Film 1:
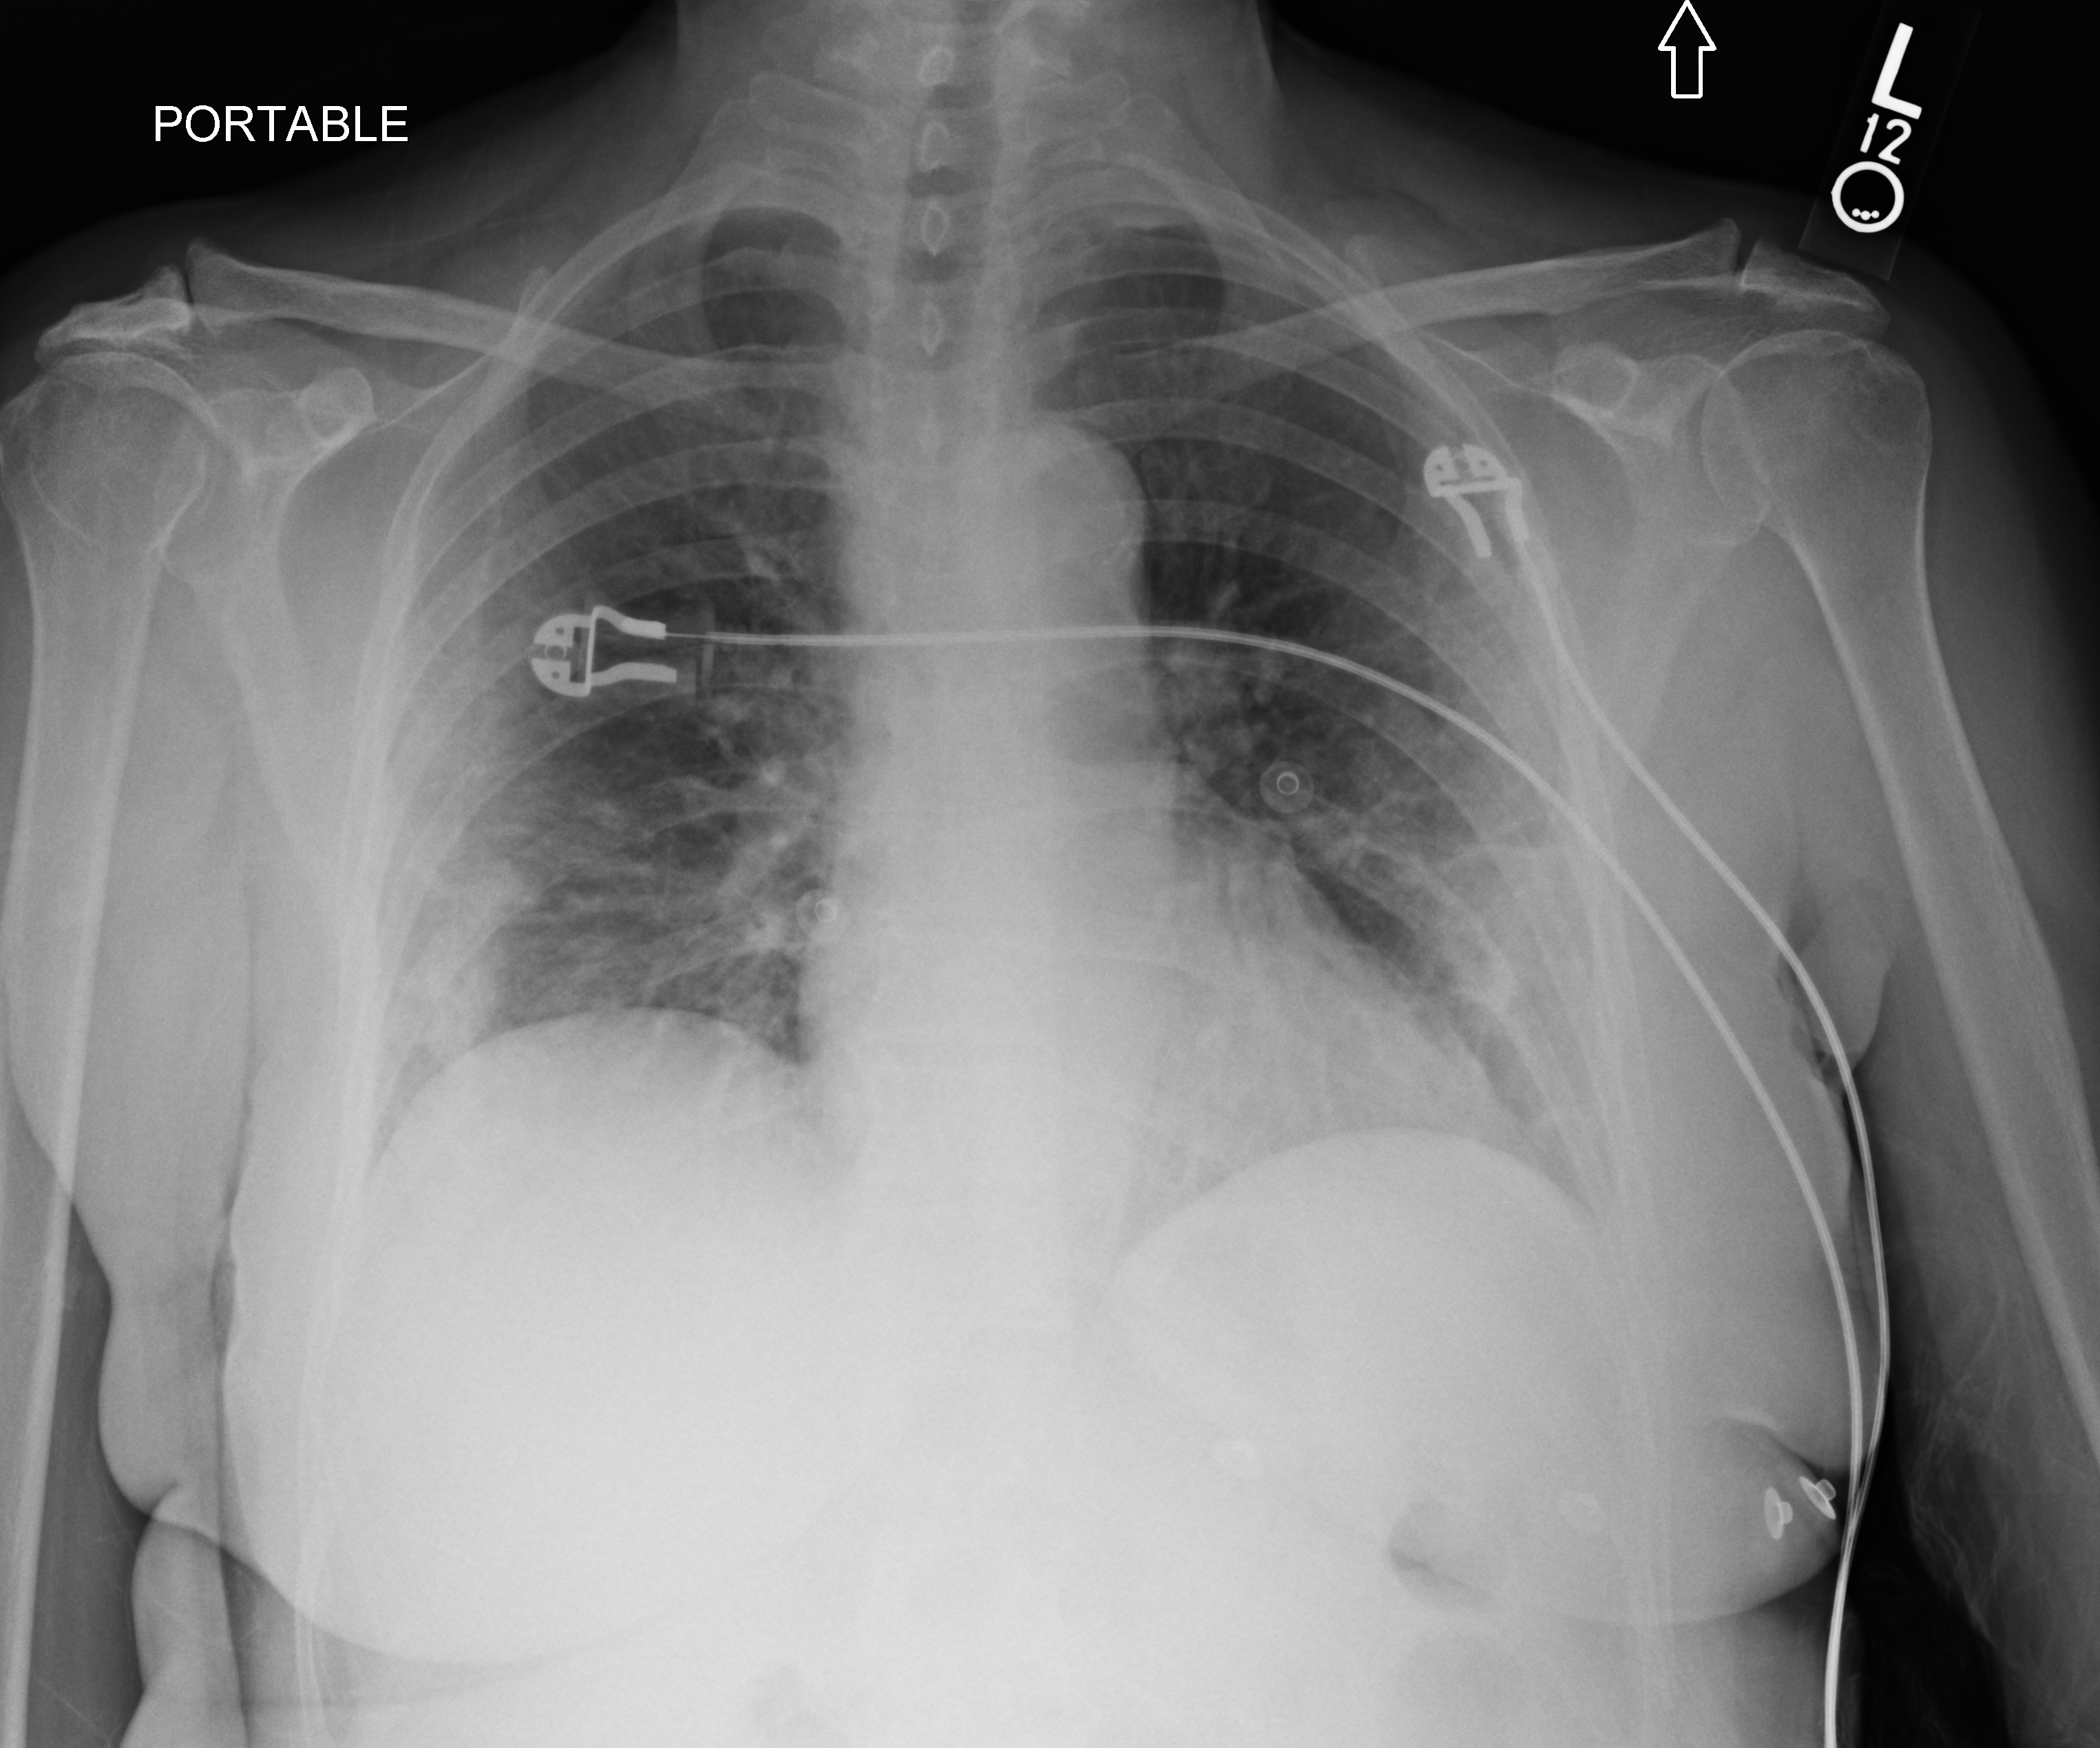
Frontal chest film.
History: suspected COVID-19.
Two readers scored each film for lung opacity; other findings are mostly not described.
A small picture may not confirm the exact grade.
Right lung: one reader saw mixed opacity, mostly ground-glass, involving 25–50%; the other saw mixed opacity, mostly consolidation, involving under 25%. Left lung: one reader saw ground-glass opacity, involving under 25%; the other saw mixed opacity, mostly ground-glass, involving under 25%.
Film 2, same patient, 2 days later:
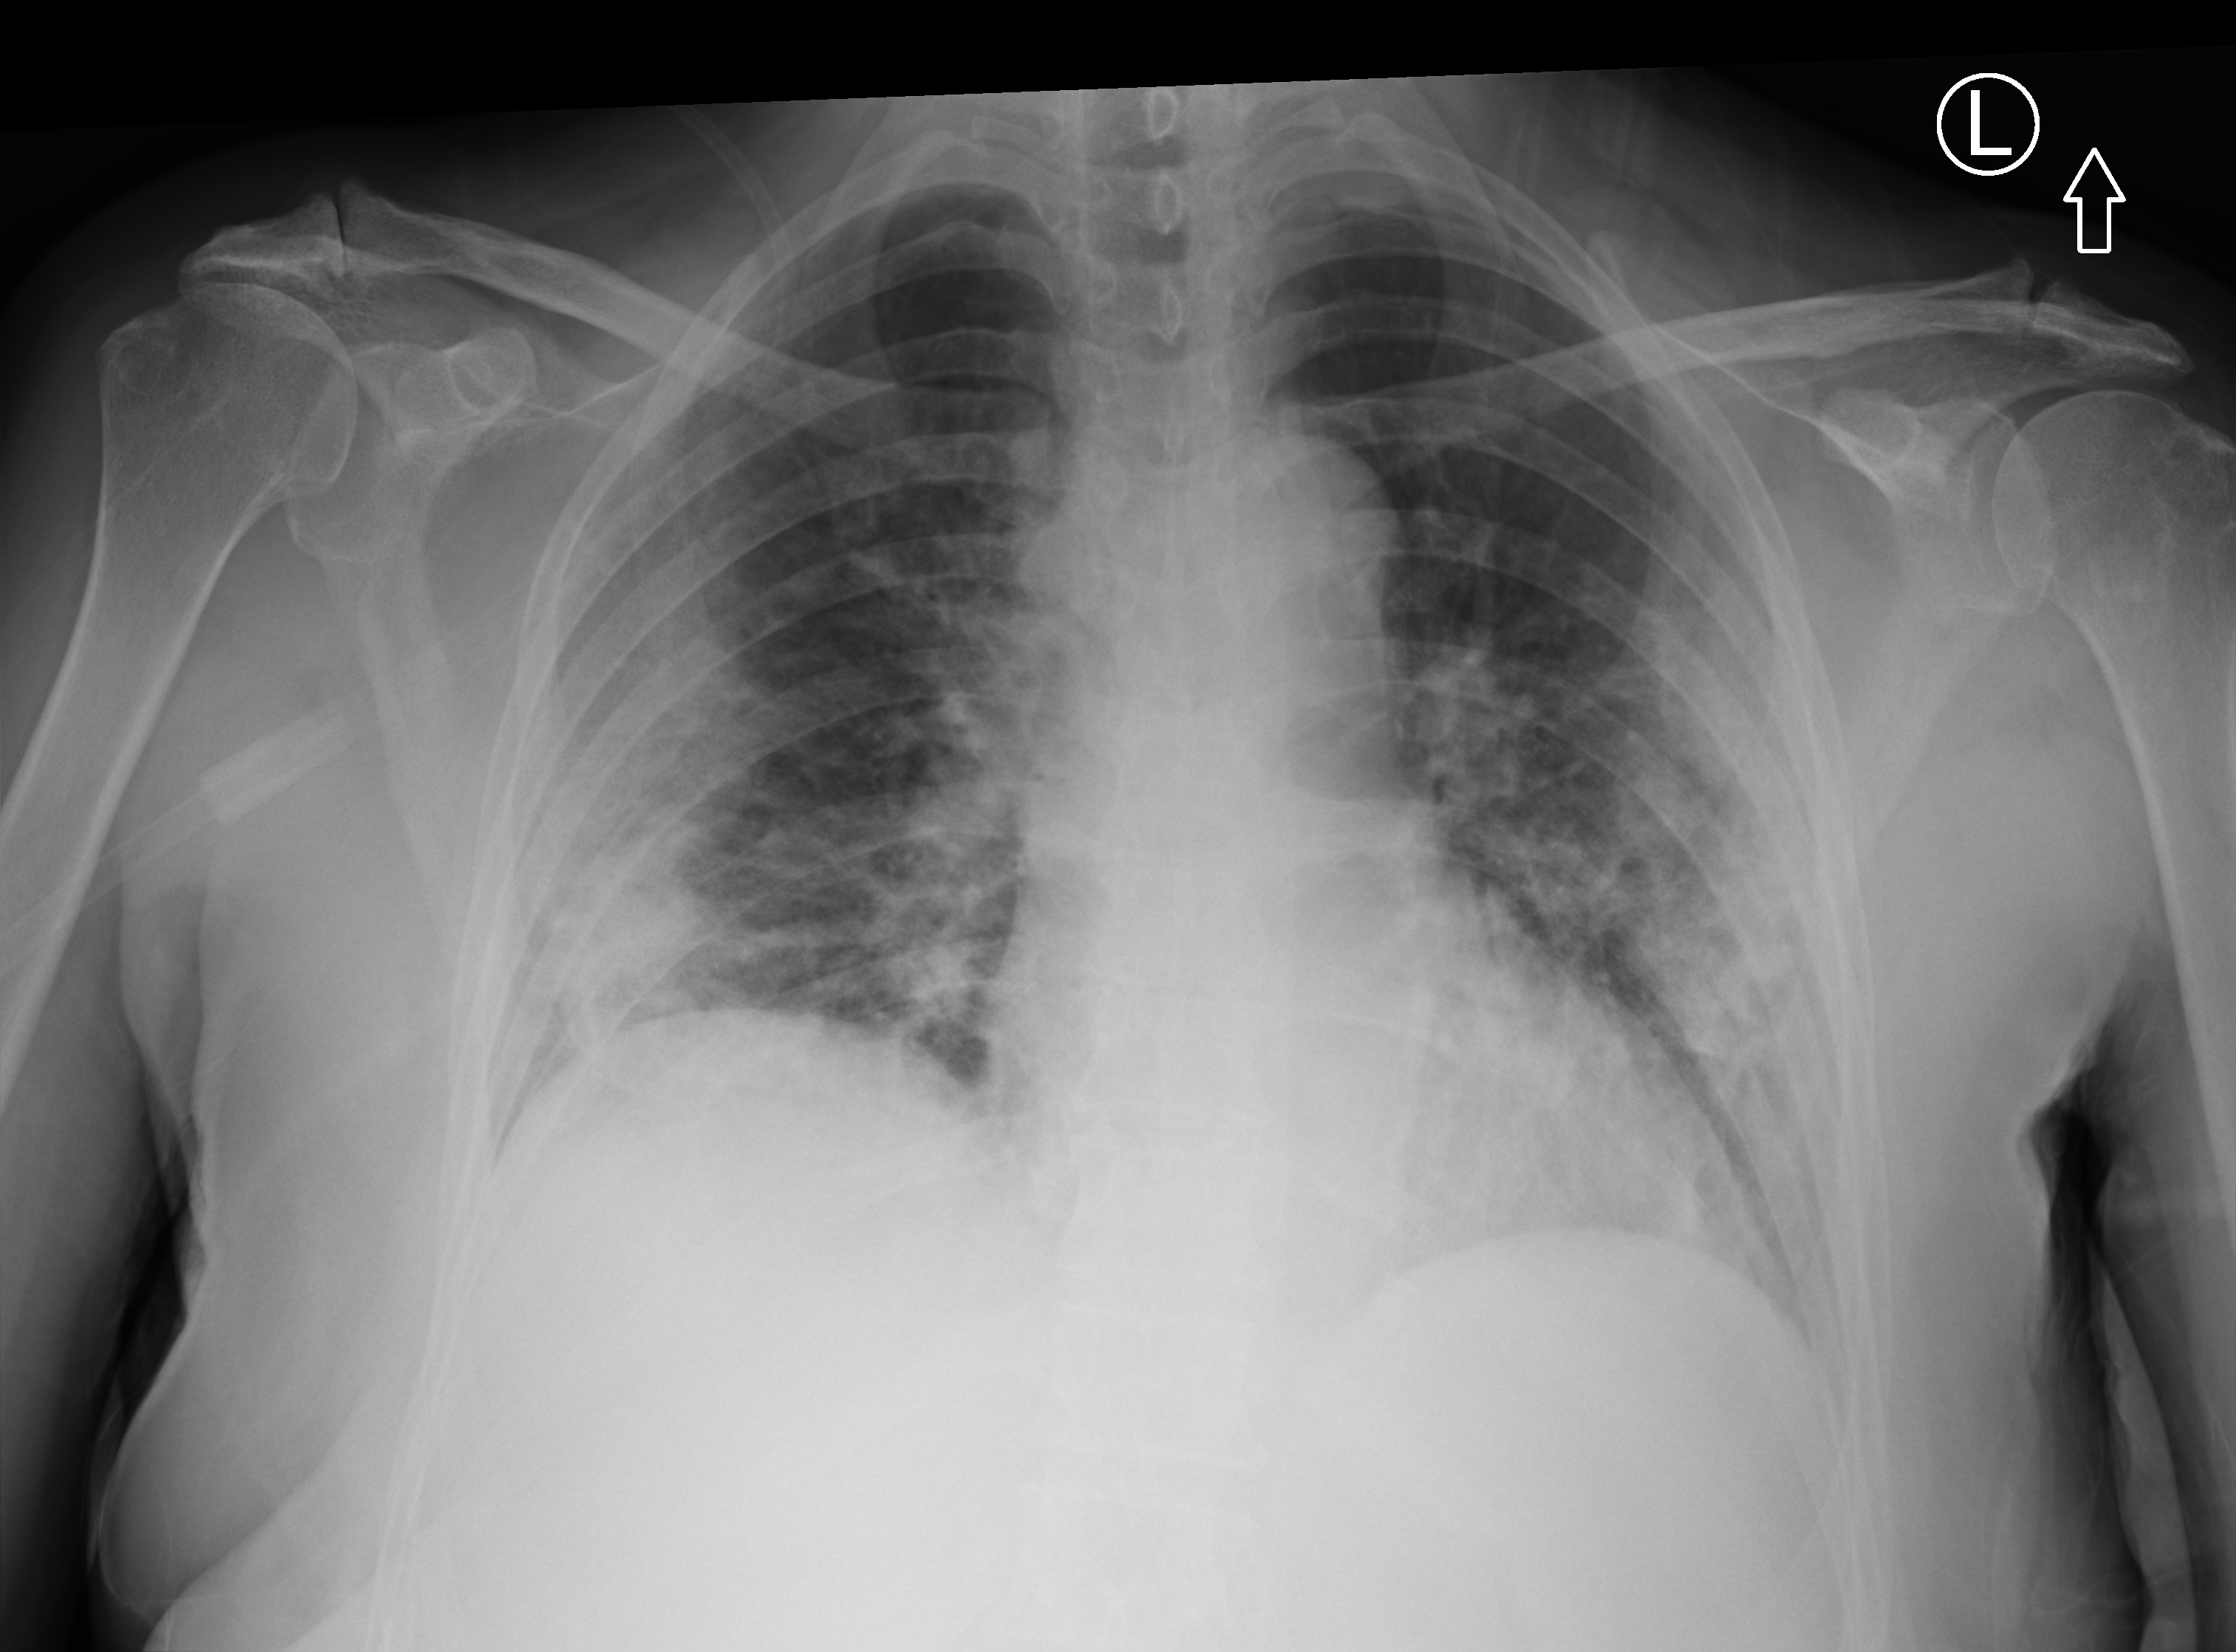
Right lung: one reader saw mixed opacity, mostly ground-glass, involving 51–75%; the other saw mixed opacity, mostly consolidation, involving 25–50%. Left lung: one reader saw mixed opacity, mostly ground-glass, involving 25–50%; the other saw mixed opacity, mostly consolidation, involving 25–50%.
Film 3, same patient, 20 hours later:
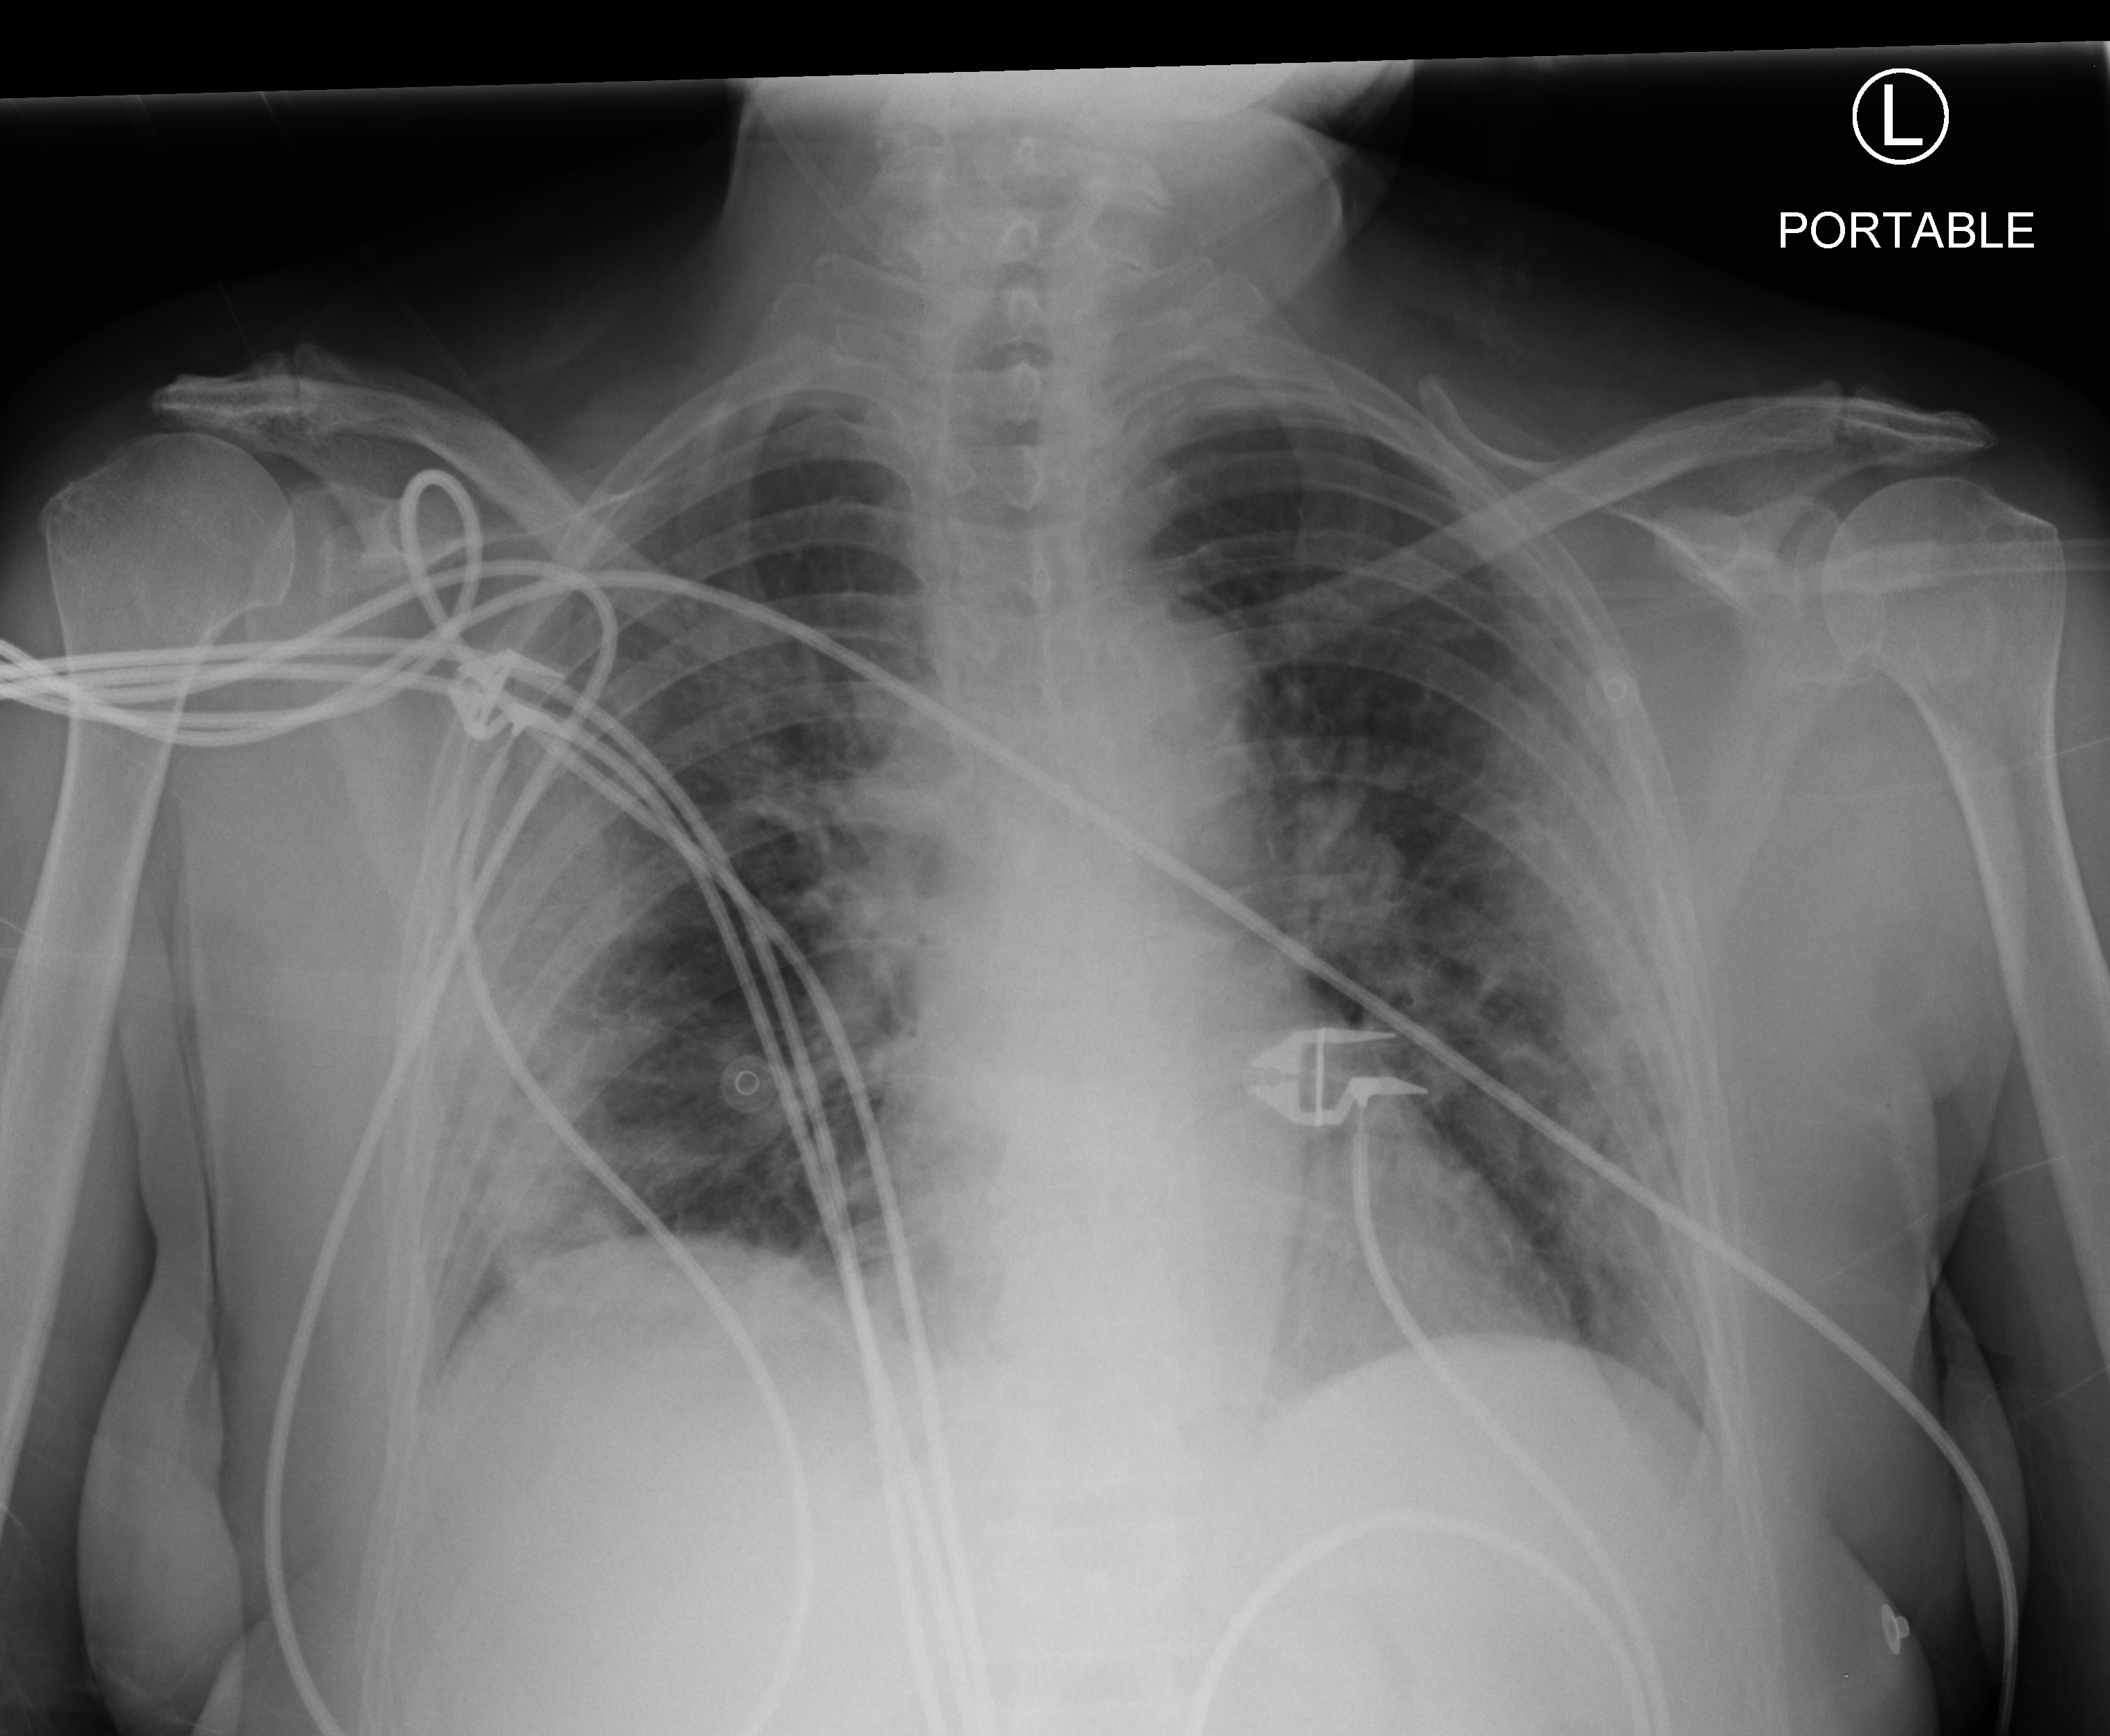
Right lung: mixed opacity, mostly ground-glass, involving 25–75% (readers differ). Left lung: ground-glass opacity, involving 25–50%.
Mean total extent rose from 2.5 of 8 on the first film to 4.5 on the last.